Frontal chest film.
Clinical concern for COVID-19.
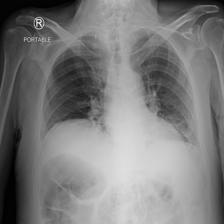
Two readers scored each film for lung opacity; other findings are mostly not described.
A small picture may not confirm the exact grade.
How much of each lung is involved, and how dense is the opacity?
Right lung: clear. Left lung: one reader saw ground-glass opacity, involving under 25%; the other saw mixed opacity, mostly ground-glass, involving under 25%.